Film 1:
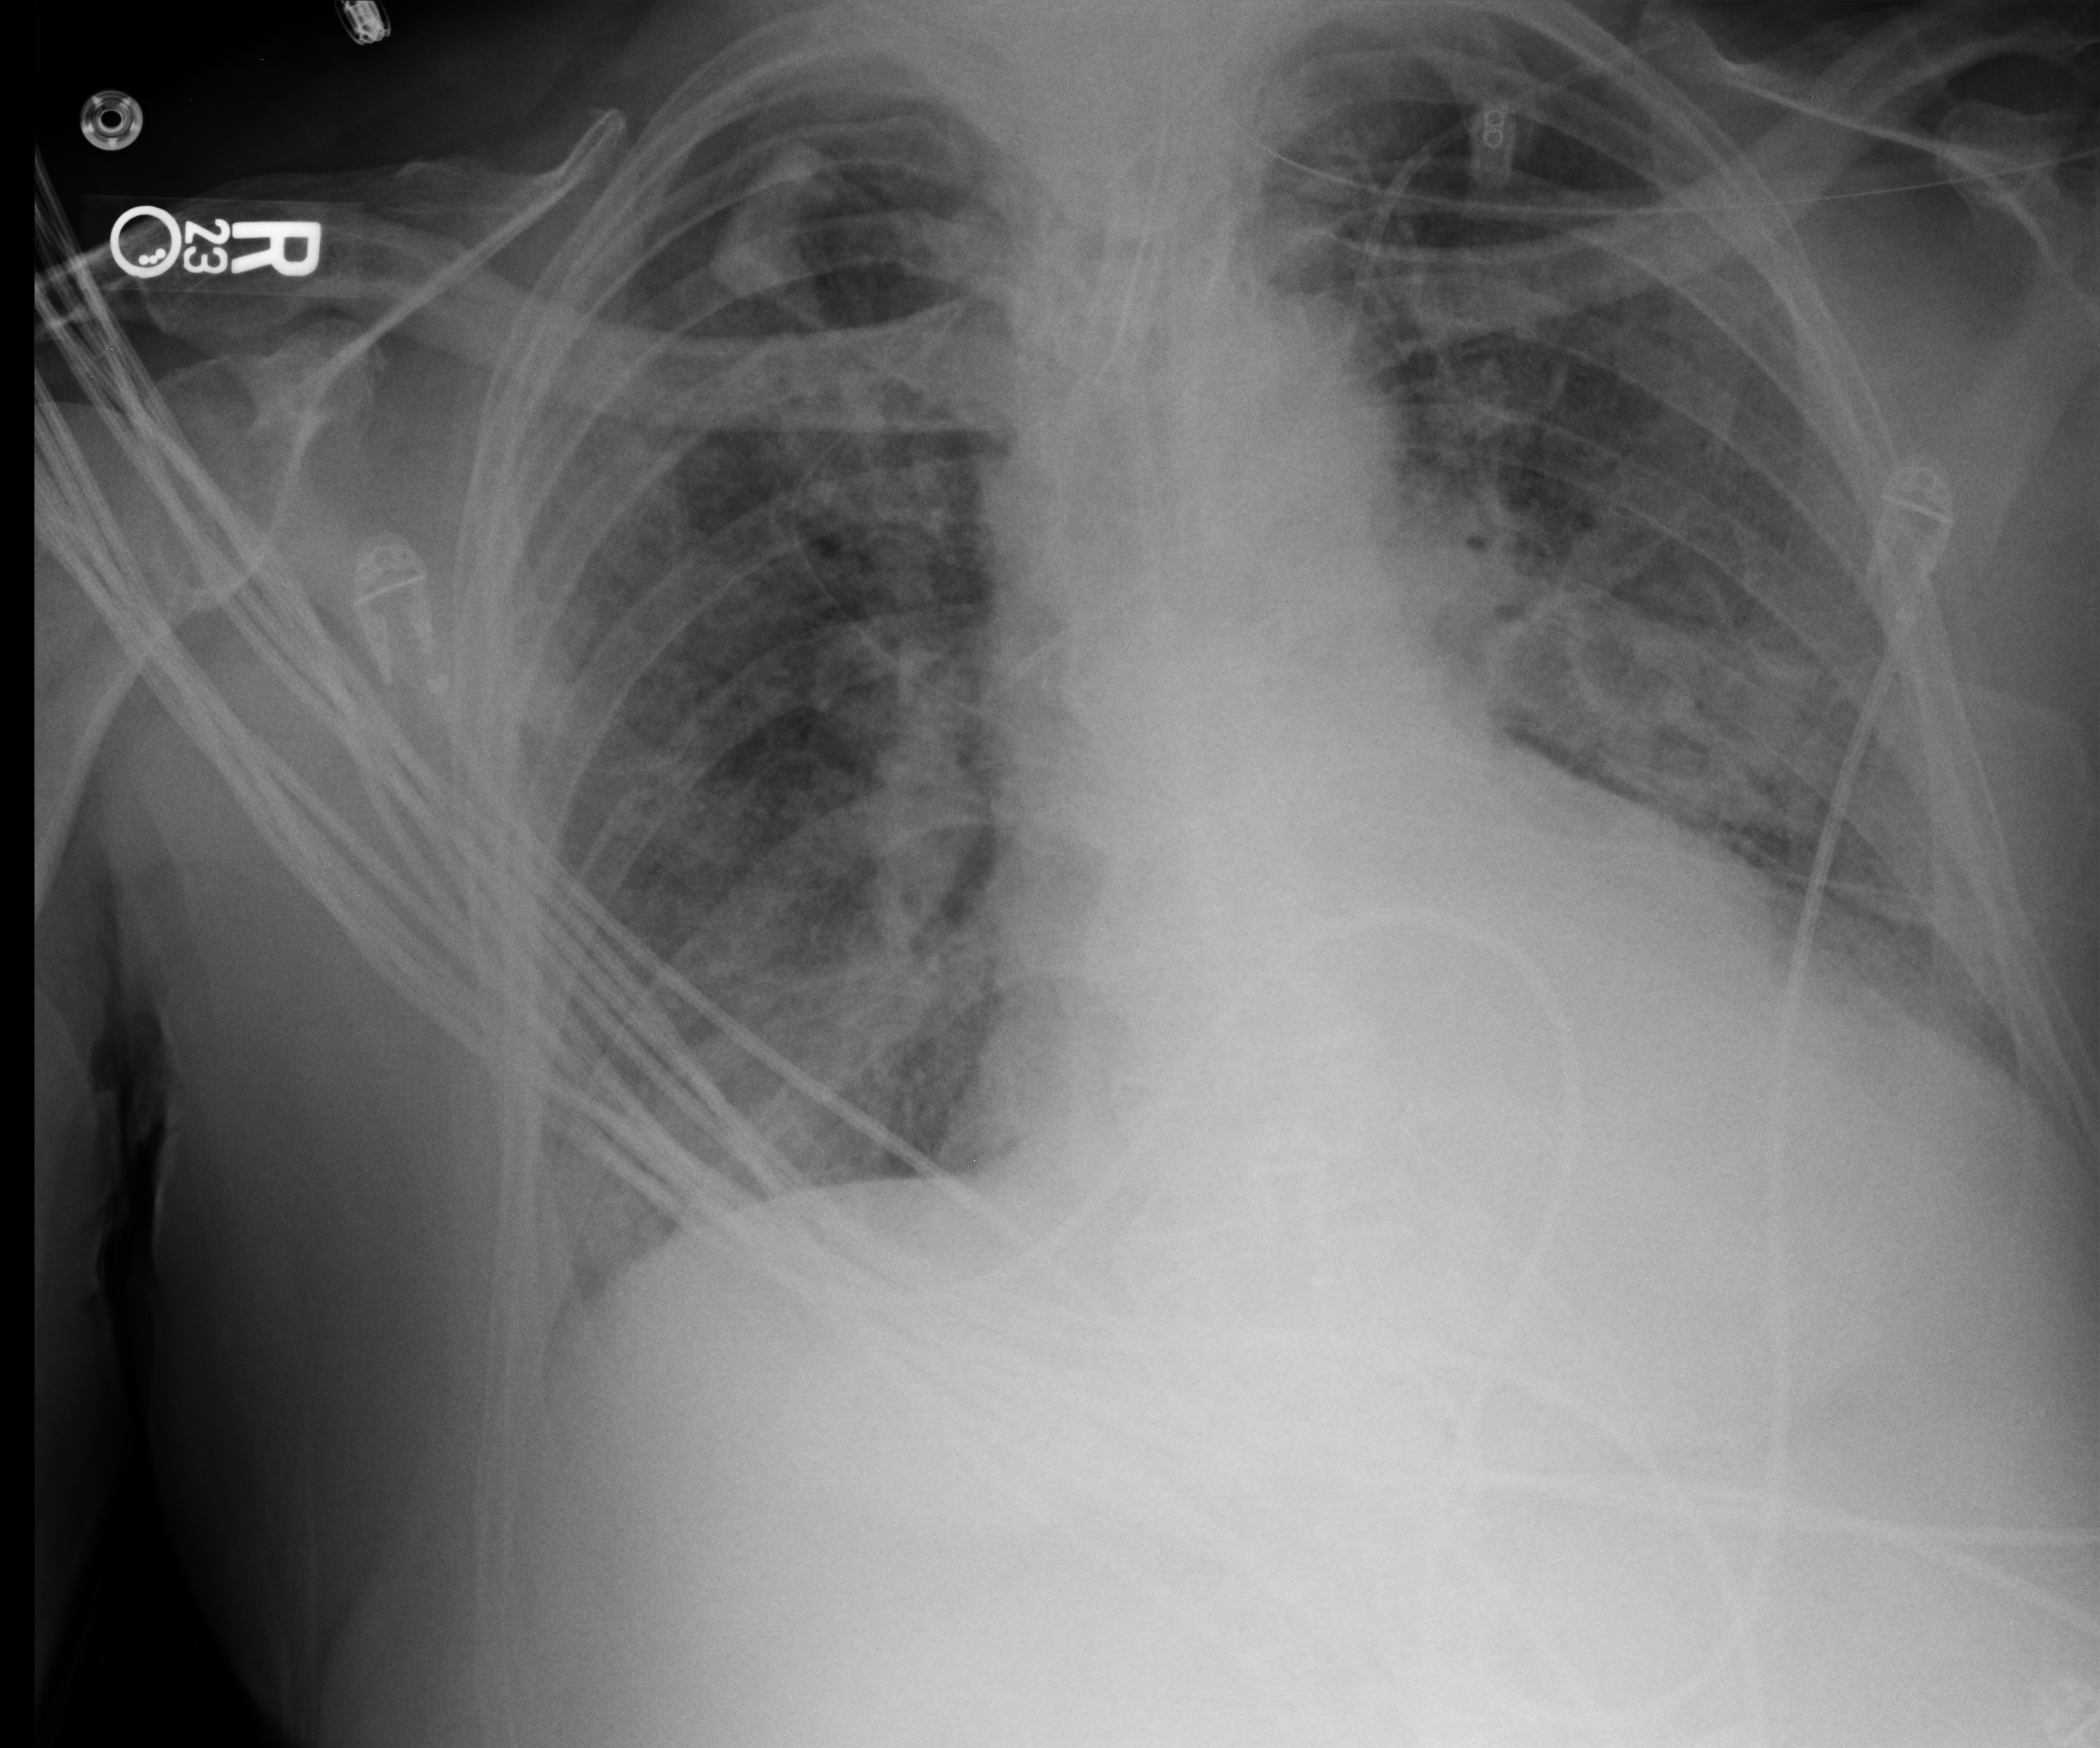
Chest X-ray, frontal view.
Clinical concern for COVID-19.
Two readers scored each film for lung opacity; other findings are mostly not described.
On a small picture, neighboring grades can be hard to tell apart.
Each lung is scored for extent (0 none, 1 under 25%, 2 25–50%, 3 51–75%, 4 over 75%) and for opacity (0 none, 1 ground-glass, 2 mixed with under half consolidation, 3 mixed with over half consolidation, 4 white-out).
{"reads": [{"right_extent": 2, "right_opacity": 1, "left_extent": 2, "left_opacity": 1}, {"right_extent": 3, "right_opacity": 1, "left_extent": 2, "left_opacity": 2}]}
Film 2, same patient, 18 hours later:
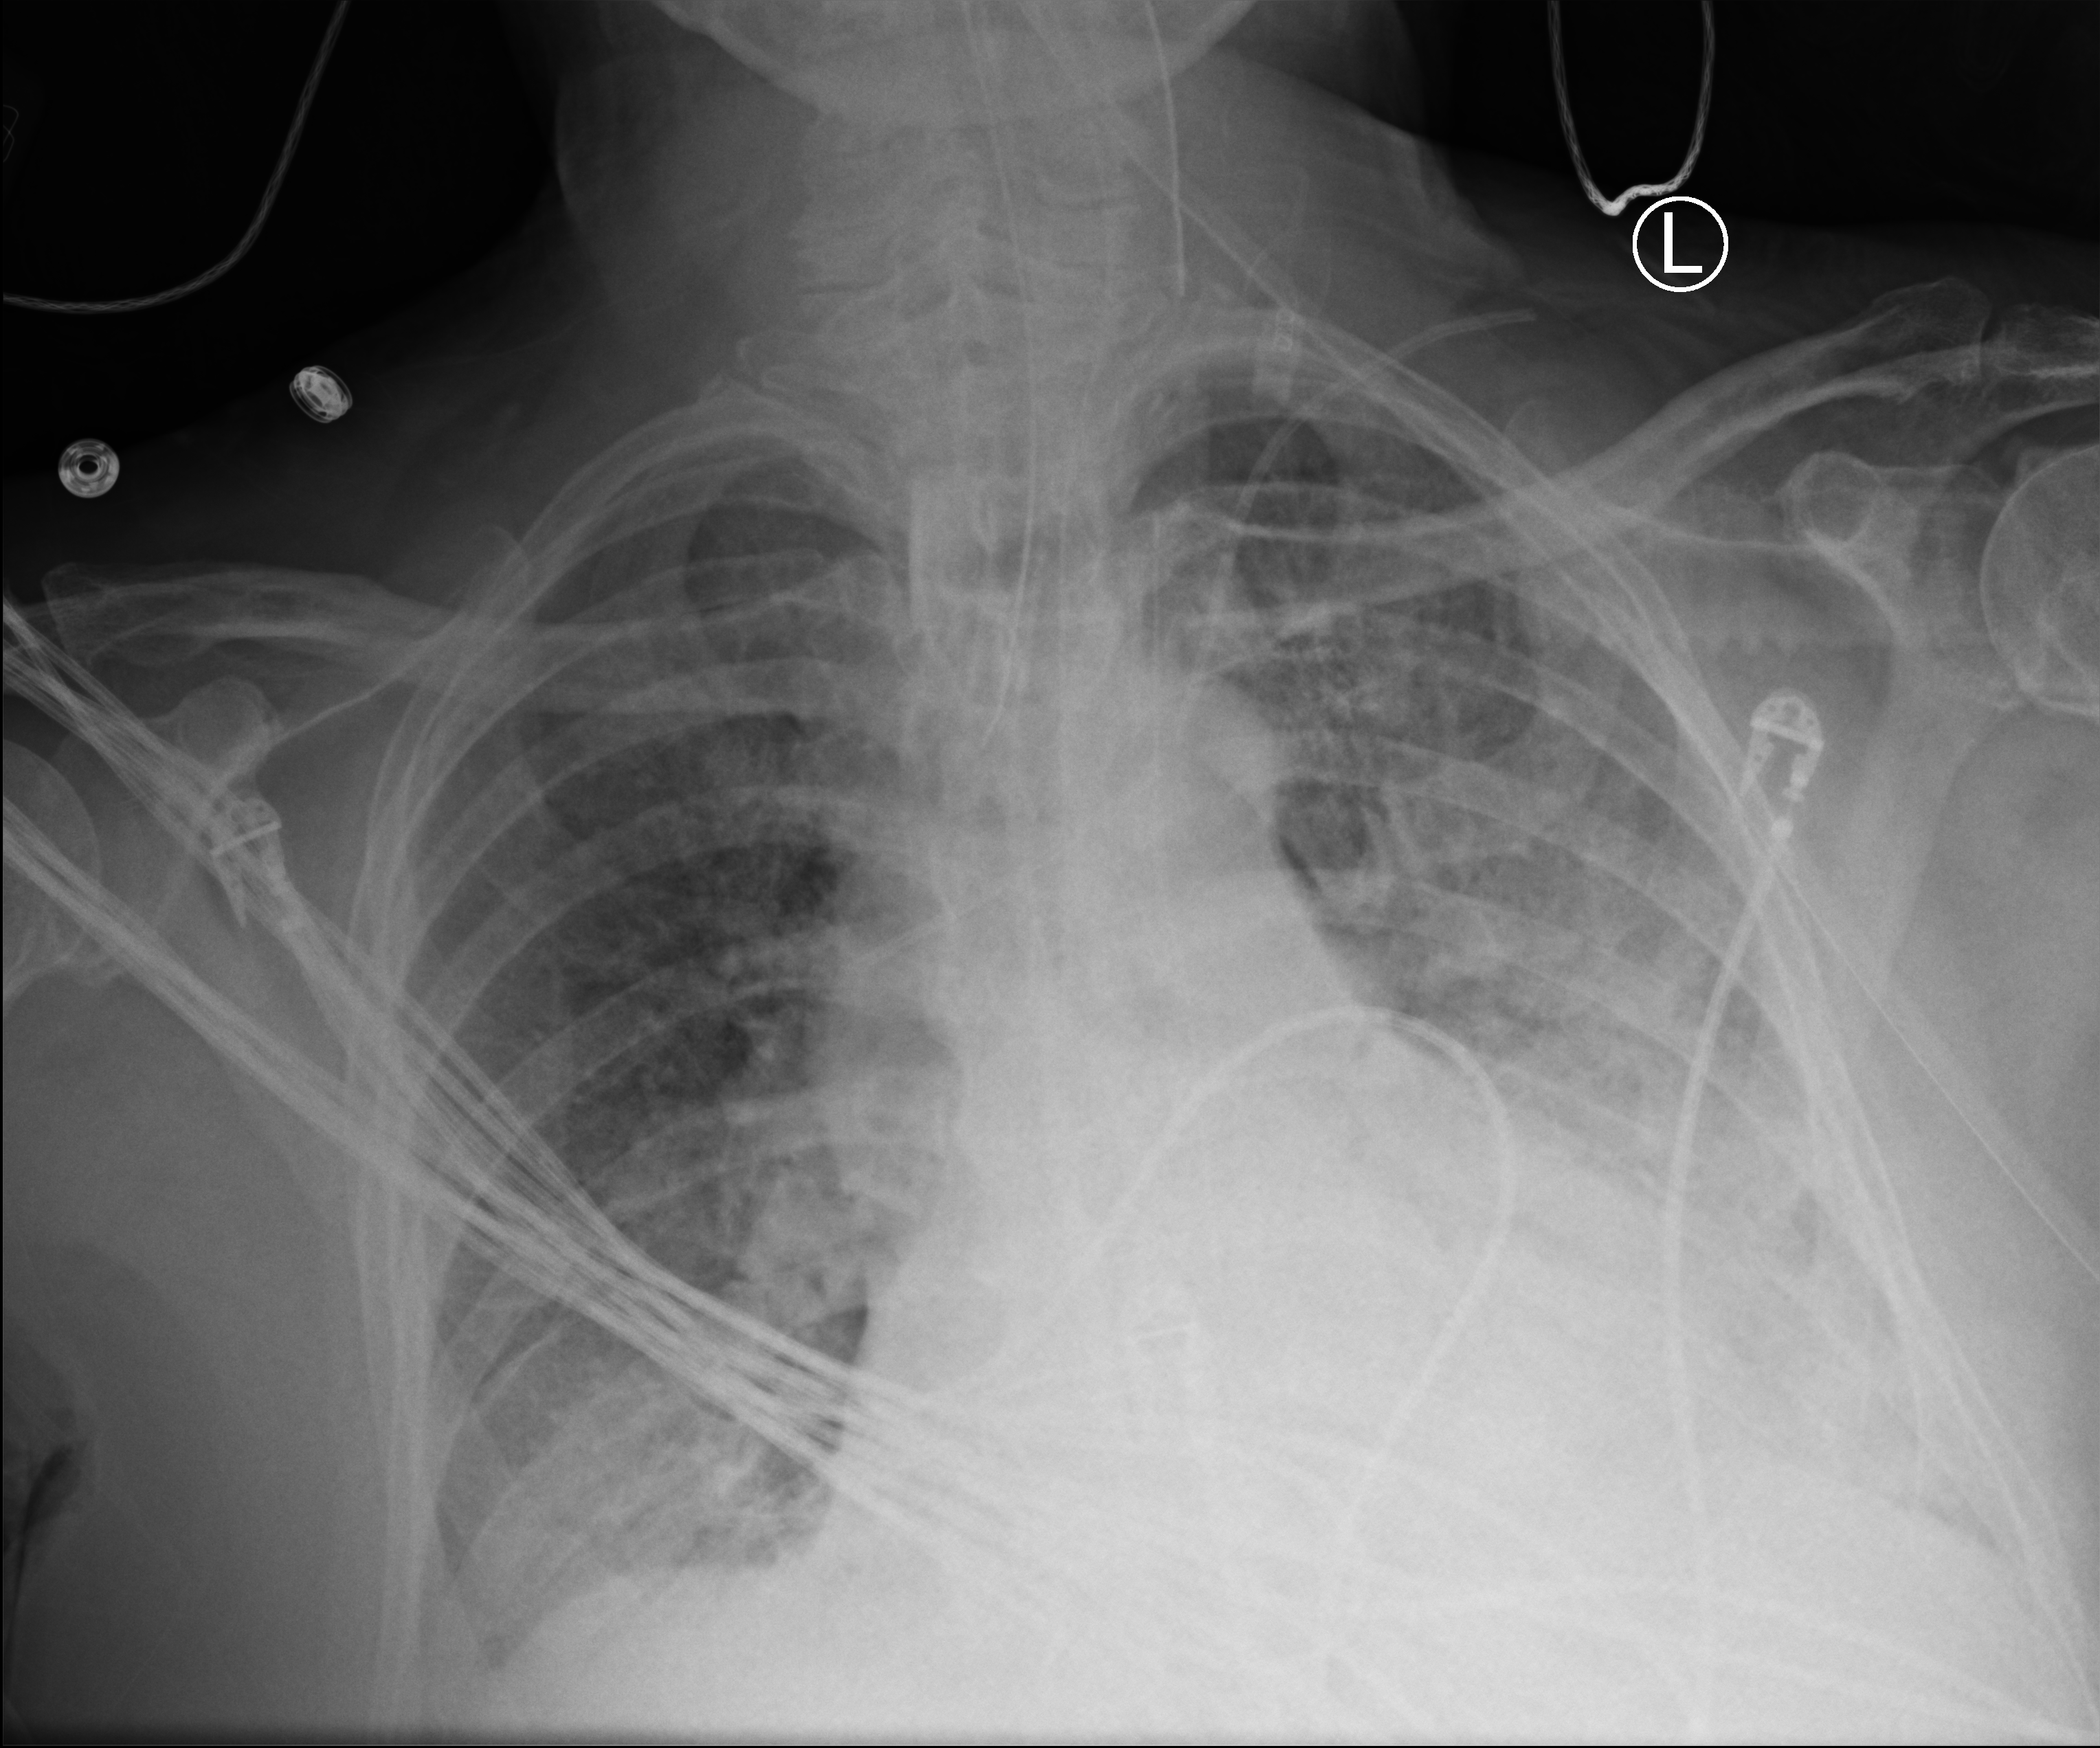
{"reads": [{"right_extent": 2, "right_opacity": 1, "left_extent": 3, "left_opacity": 1}, {"right_extent": 1, "right_opacity": 1, "left_extent": 3, "left_opacity": 2}]}
The first and last films have the same mean total extent, 4.5 of 8.